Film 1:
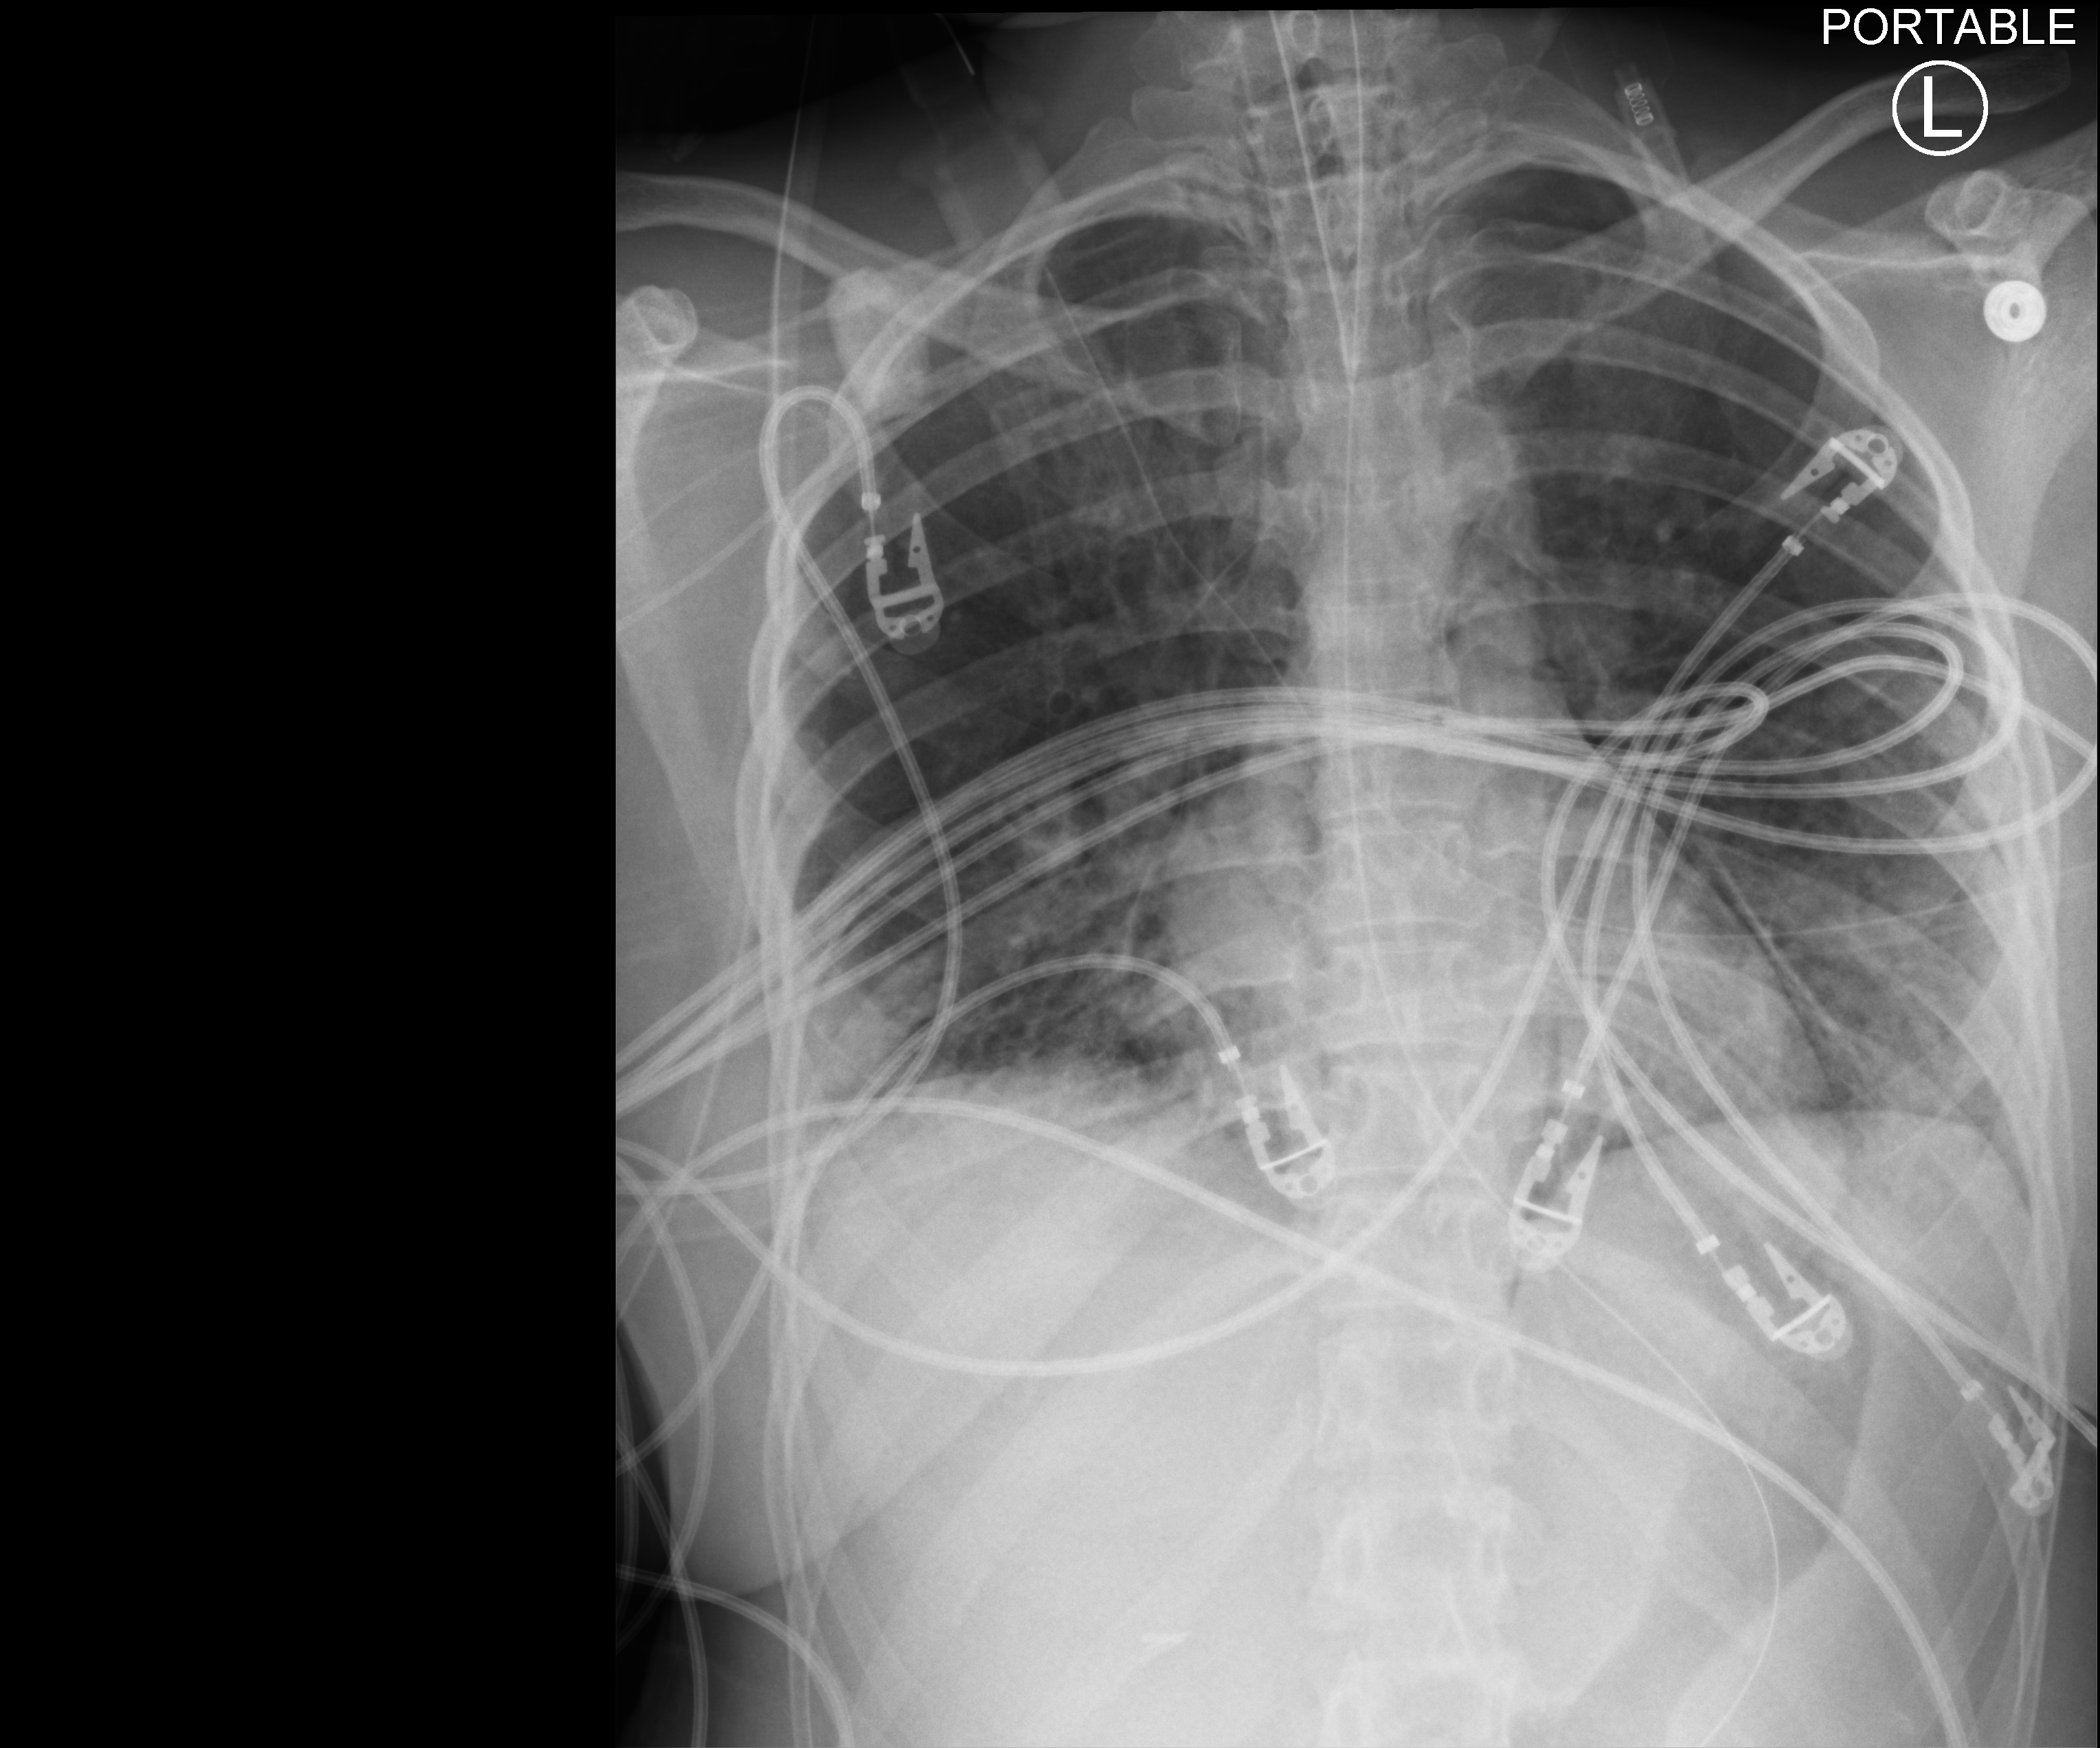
Frontal chest film.
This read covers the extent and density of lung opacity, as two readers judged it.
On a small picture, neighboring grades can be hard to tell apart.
Right lung: one reader saw mixed opacity, mostly ground-glass, involving 25–50%; the other saw ground-glass opacity, involving under 25%. Left lung: one reader saw mixed opacity, mostly ground-glass, involving 25–50%; the other saw ground-glass opacity, involving under 25%.
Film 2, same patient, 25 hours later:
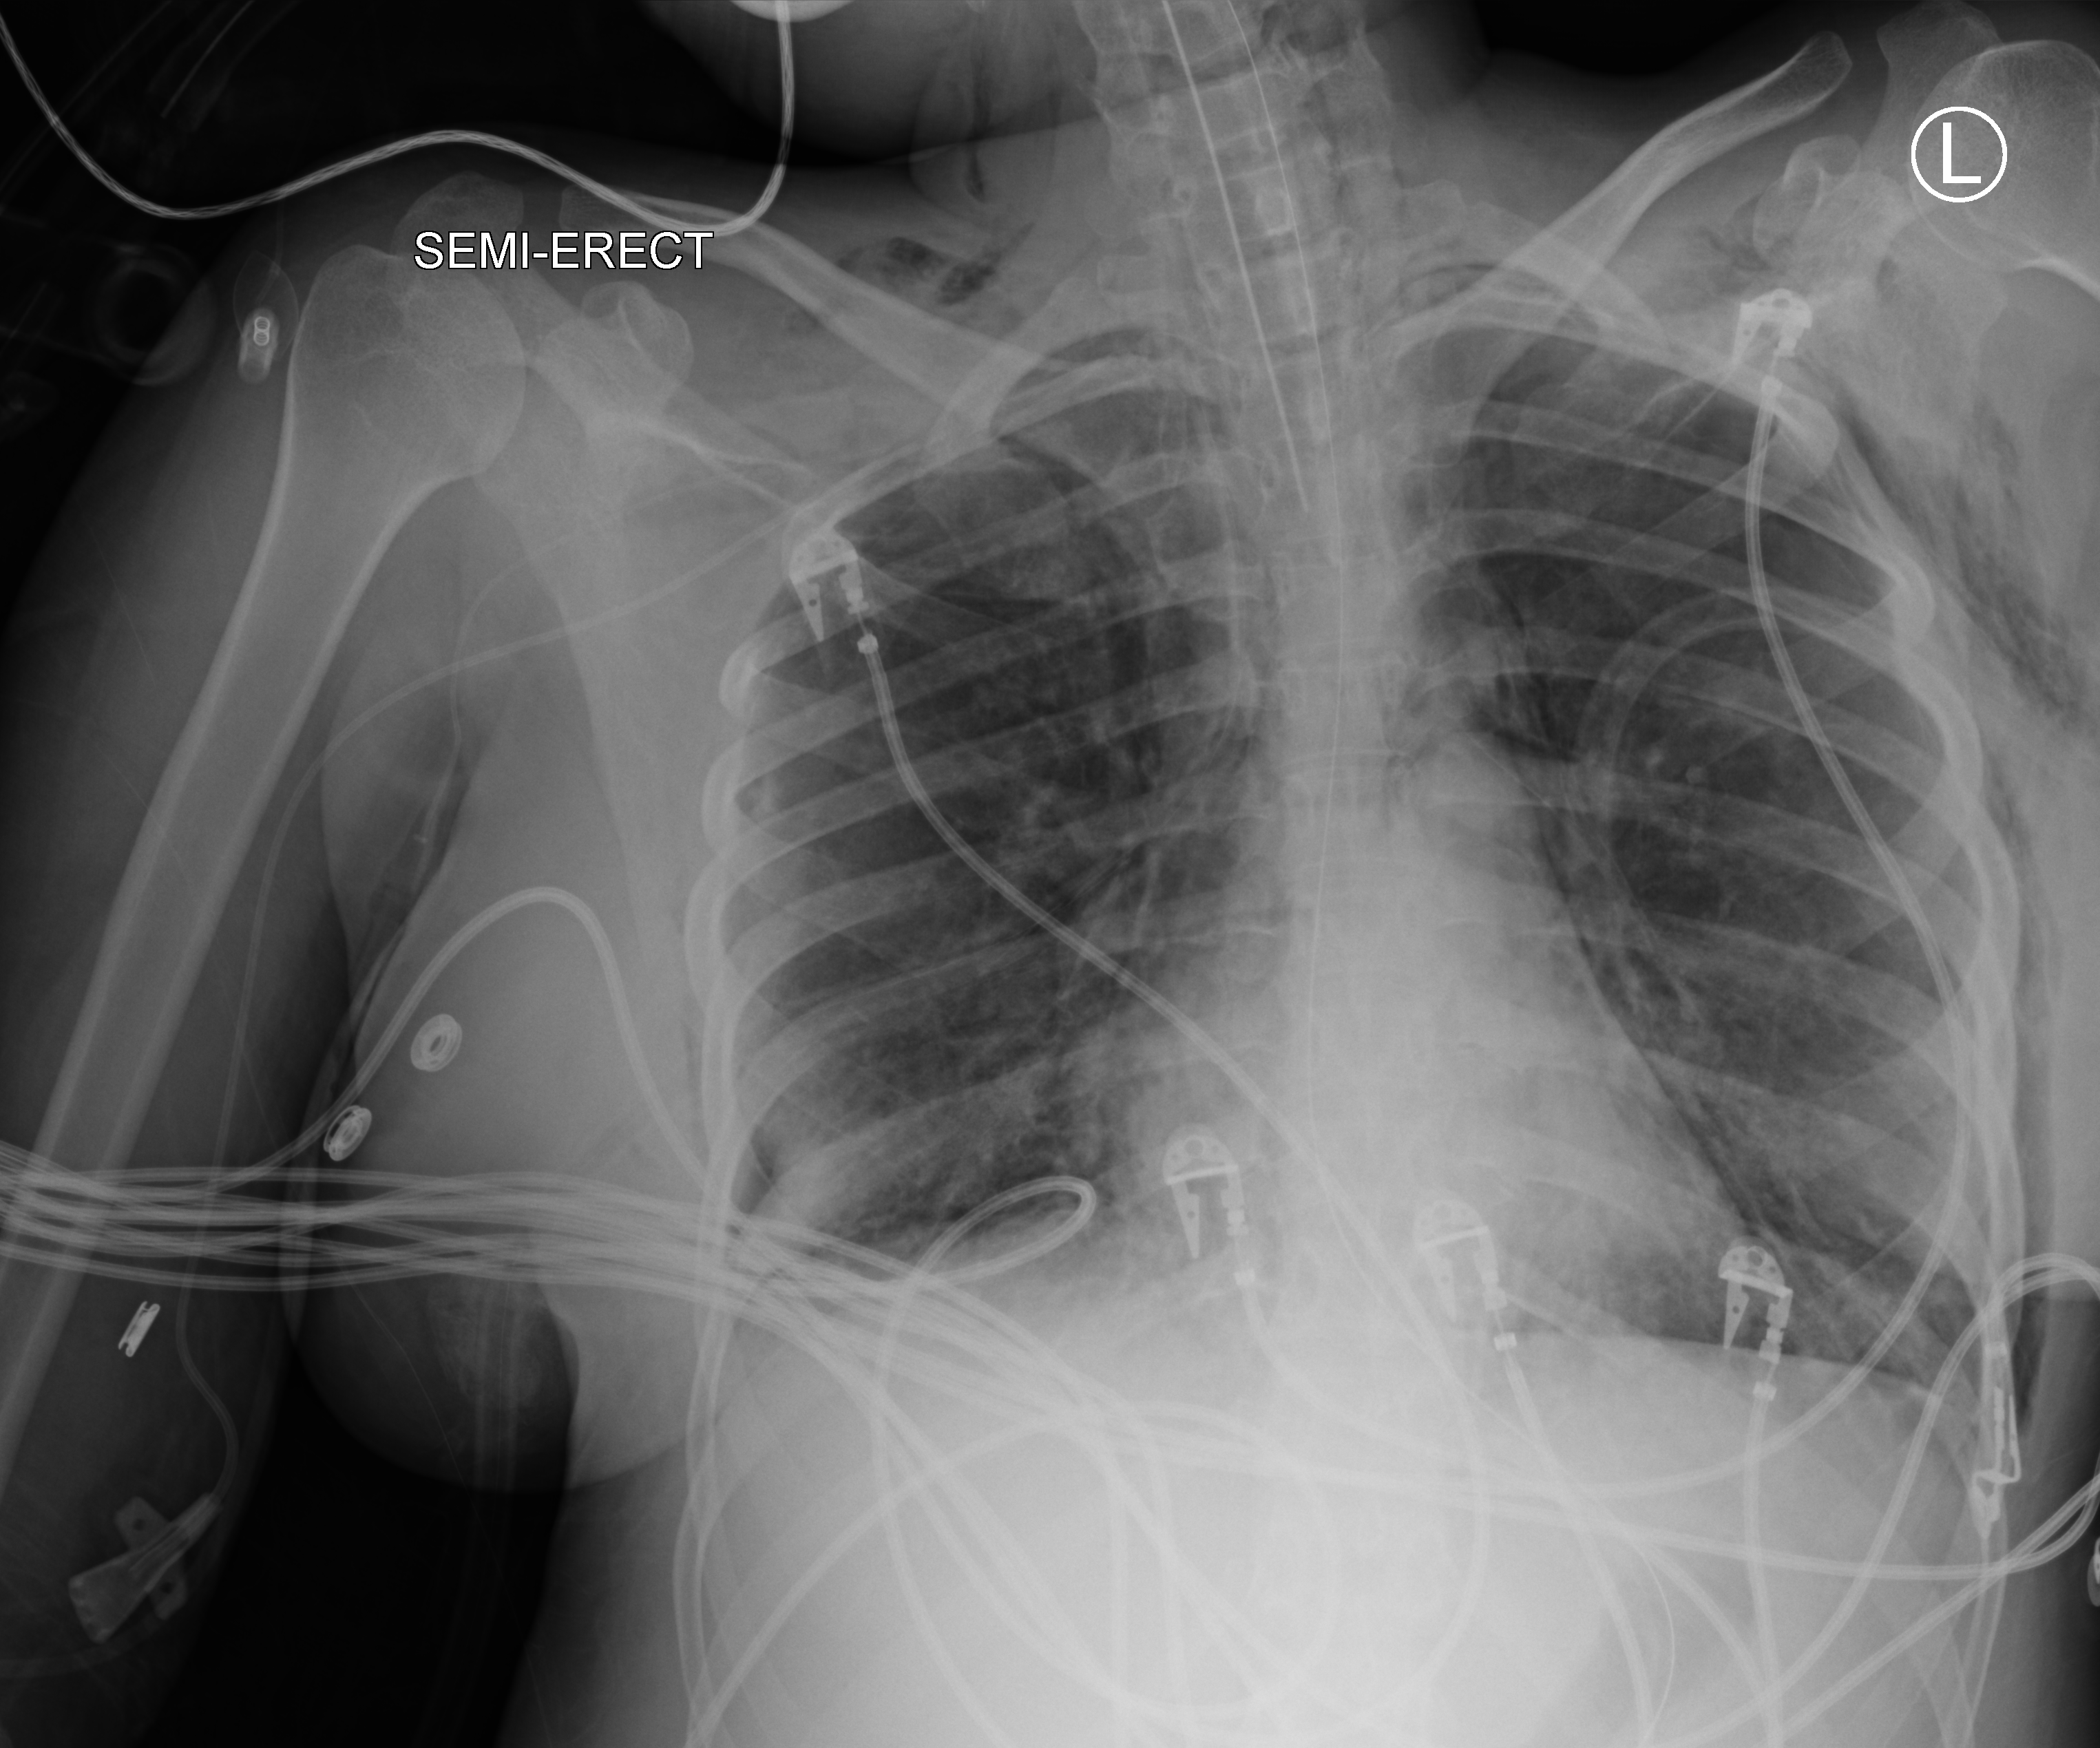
Right lung: one reader saw mixed opacity, mostly consolidation, involving 25–50%; the other saw ground-glass opacity, involving under 25%. Left lung: ground-glass opacity, involving under 25%.
Mean total extent fell from 3 of 8 on the first film to 2.5 on the last.